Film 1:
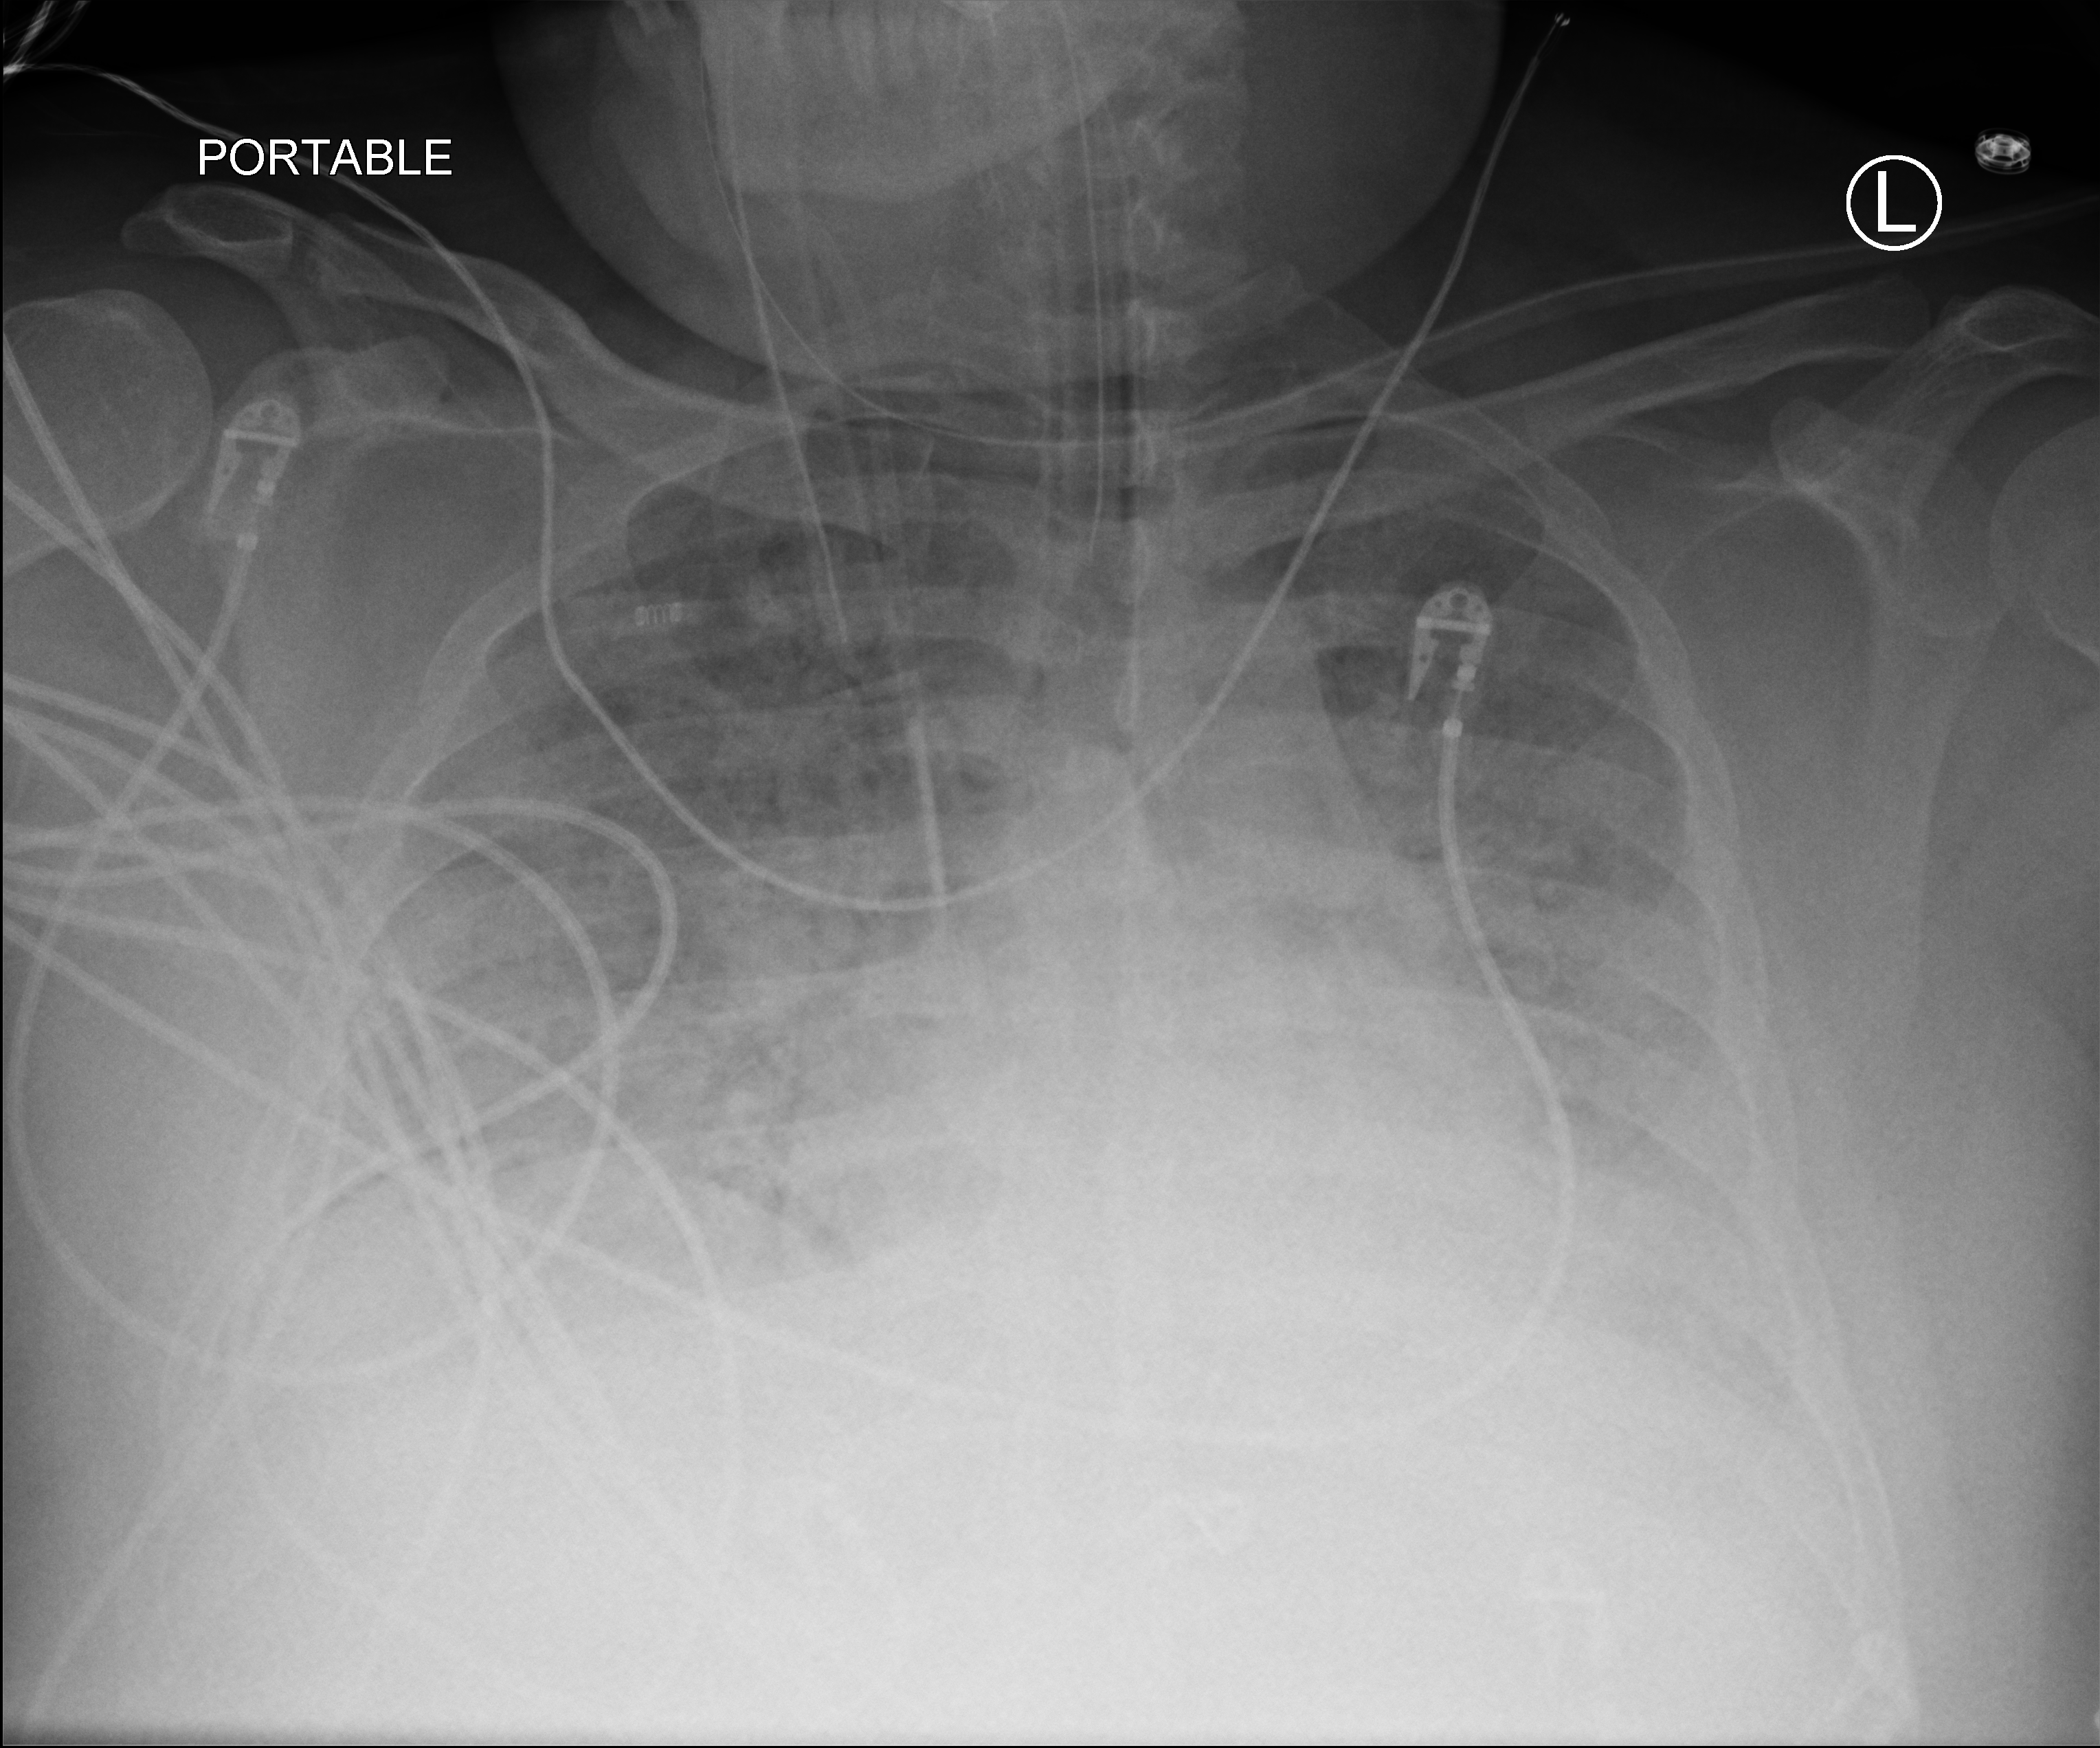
Frontal chest film.
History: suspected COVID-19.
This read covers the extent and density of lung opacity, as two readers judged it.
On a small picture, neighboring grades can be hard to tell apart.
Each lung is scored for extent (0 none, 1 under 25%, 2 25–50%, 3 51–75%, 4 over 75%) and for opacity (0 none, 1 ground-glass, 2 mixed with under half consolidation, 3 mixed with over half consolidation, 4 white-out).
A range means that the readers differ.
Right lung extent 4, opacity 2–3; left lung extent 4, opacity 2–3. Mean totals: extent 8 of 8, opacity 5 of 8.
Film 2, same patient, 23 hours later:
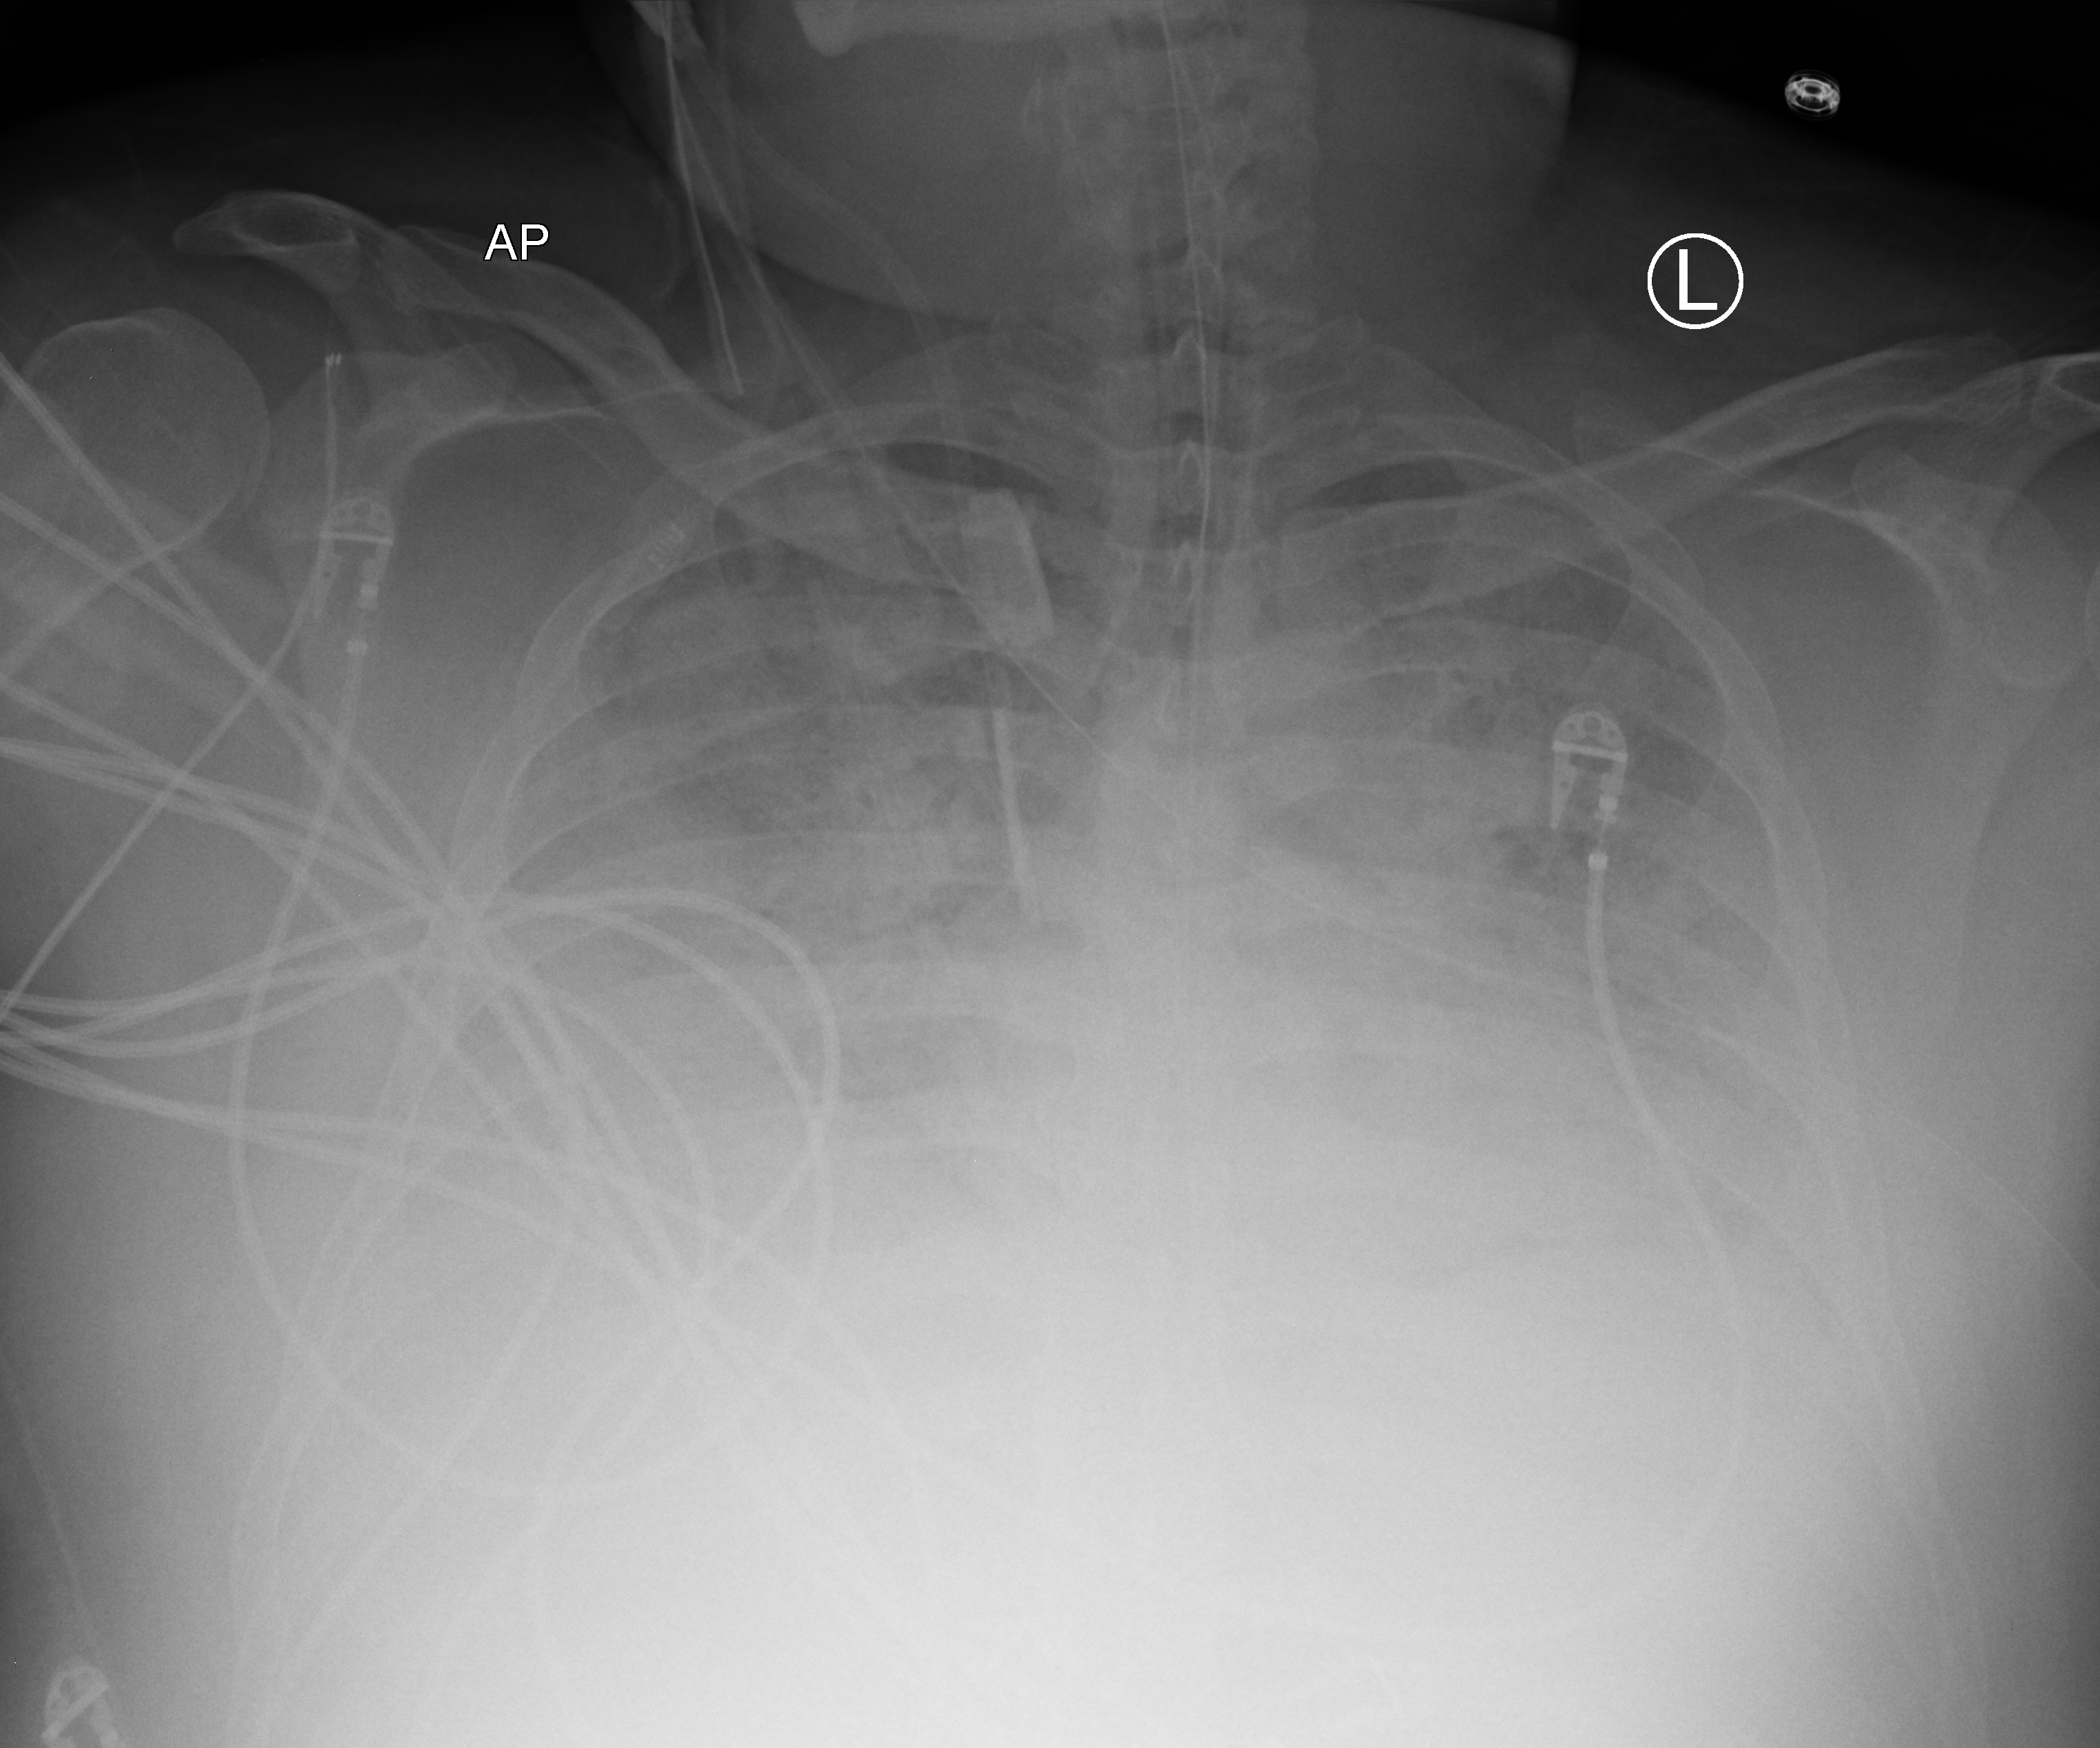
Right lung extent 4, opacity 4; left lung extent 4, opacity 3. Mean totals: extent 8 of 8, opacity 7 of 8.
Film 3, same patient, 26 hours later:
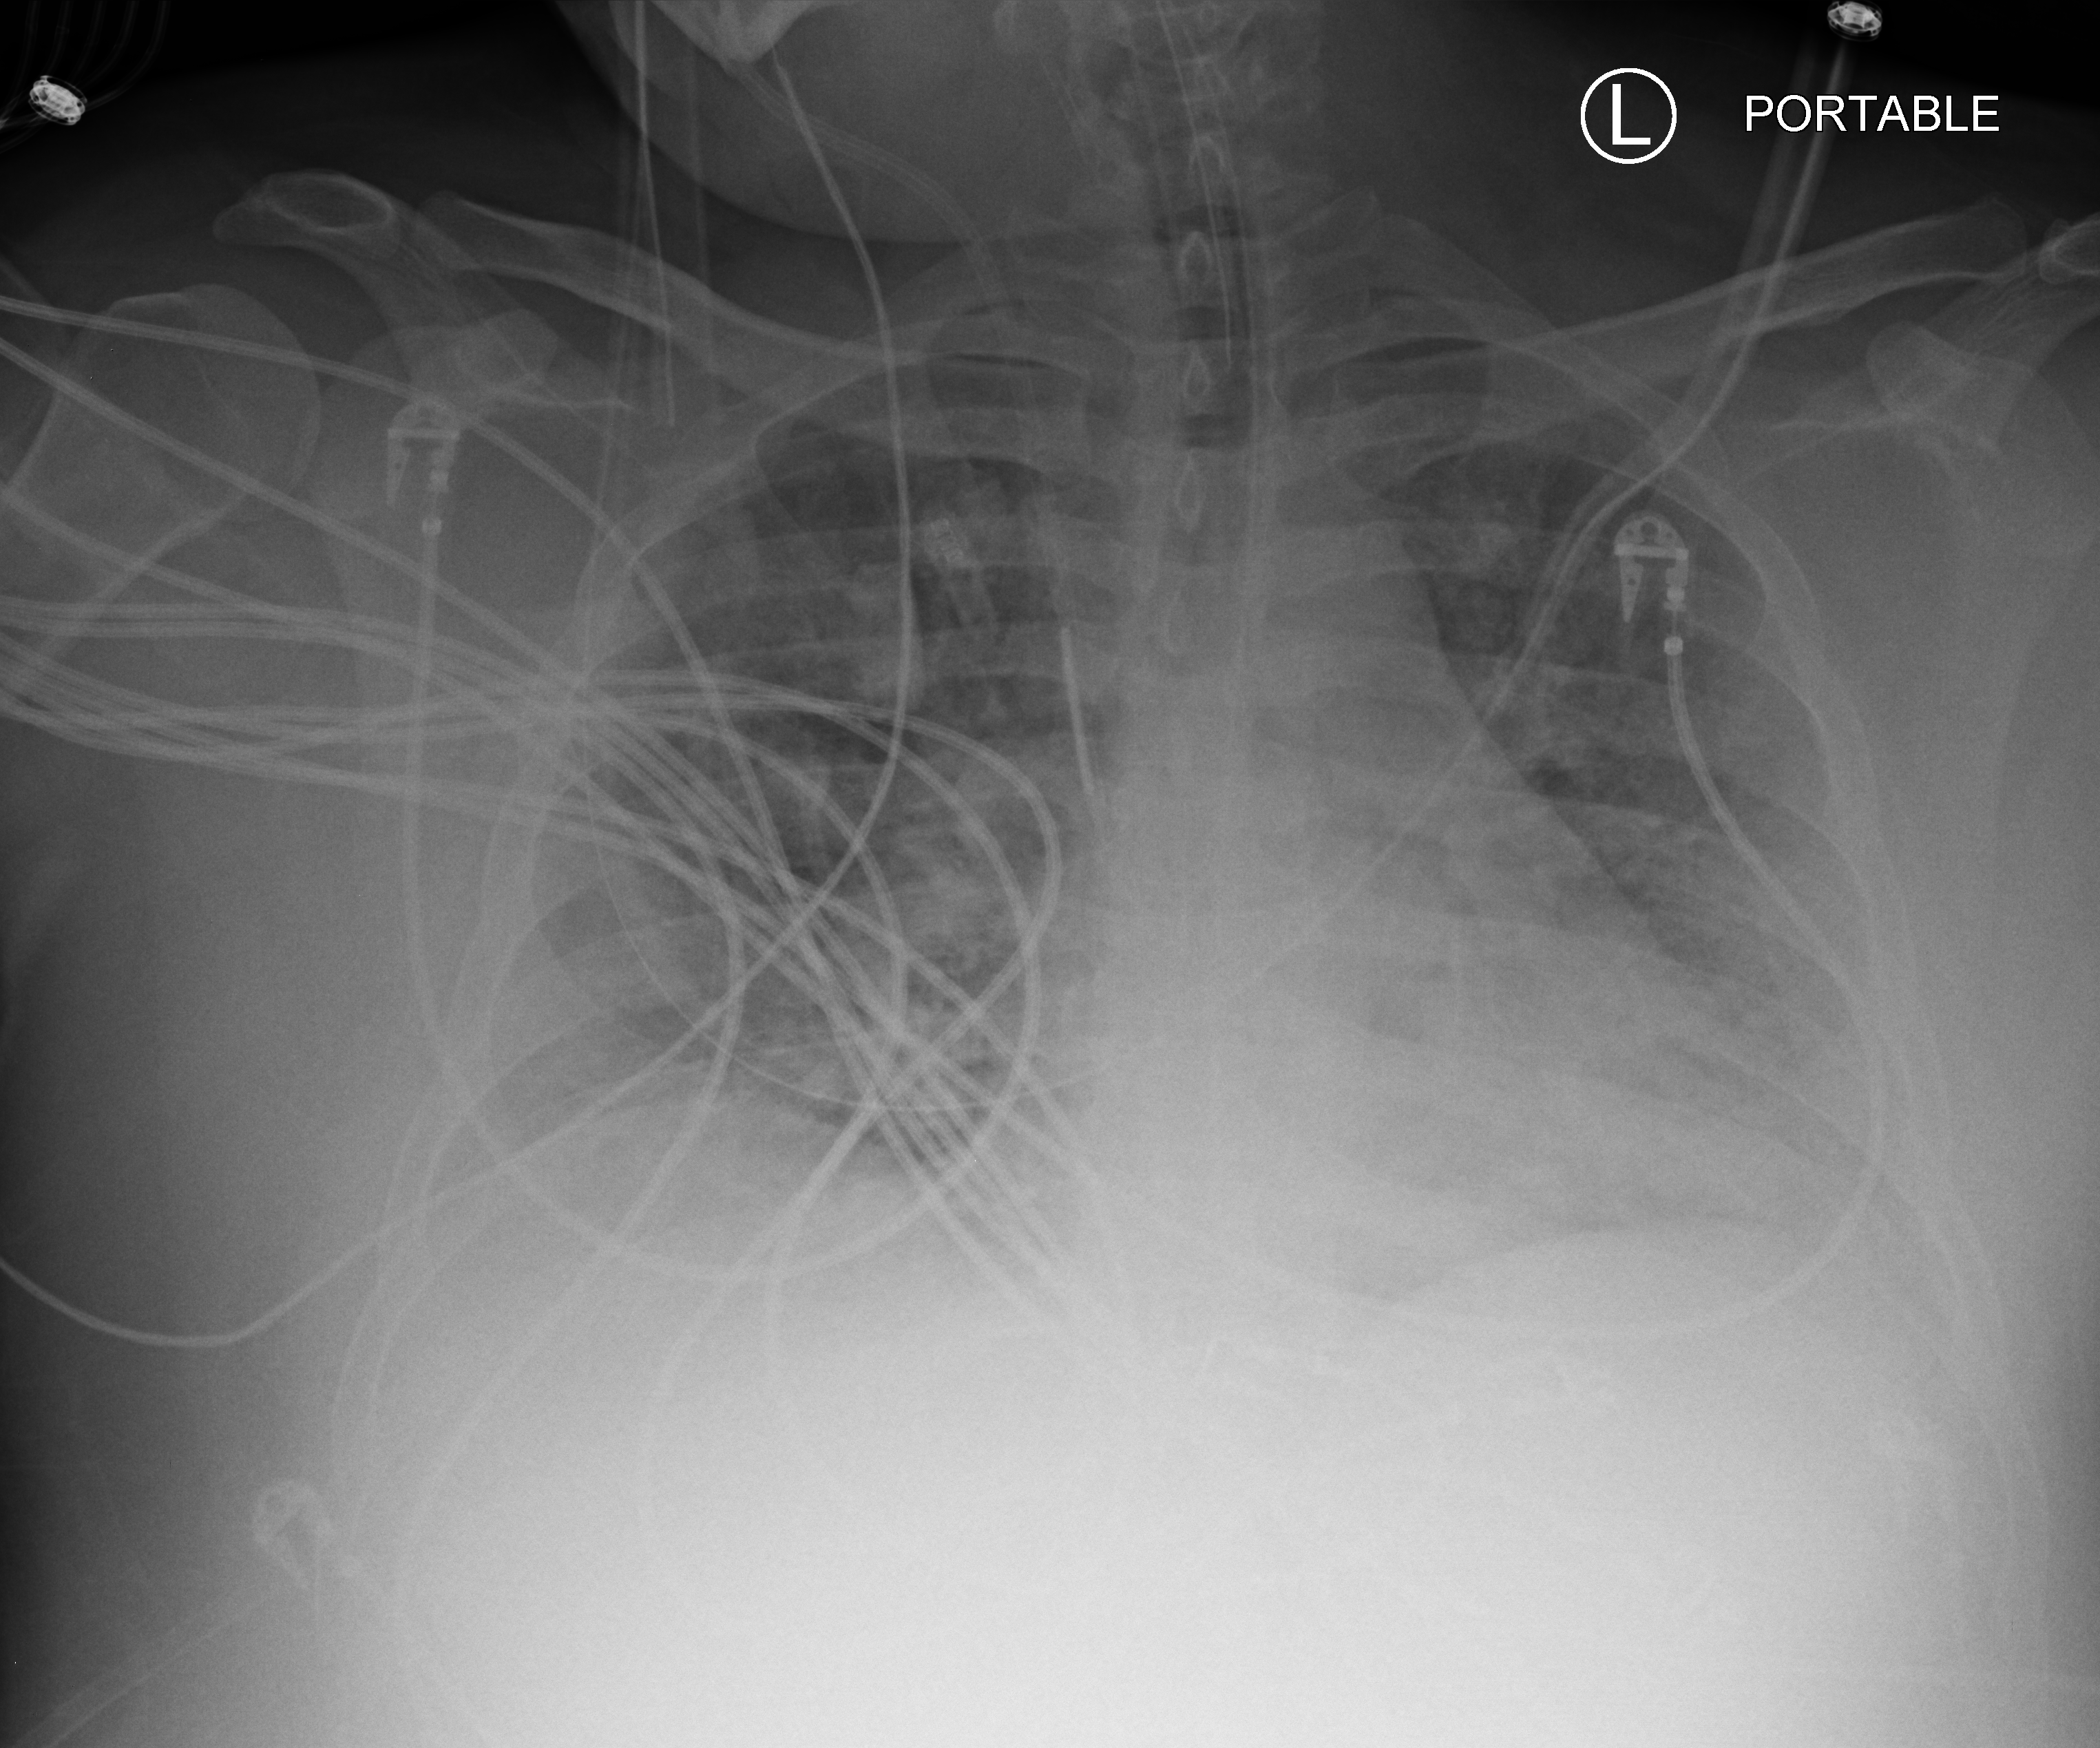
Right lung extent 4, opacity 1–2; left lung extent 4, opacity 1–2. Mean totals: extent 8 of 8, opacity 3 of 8.
The first and last films have the same mean total extent, 8 of 8.